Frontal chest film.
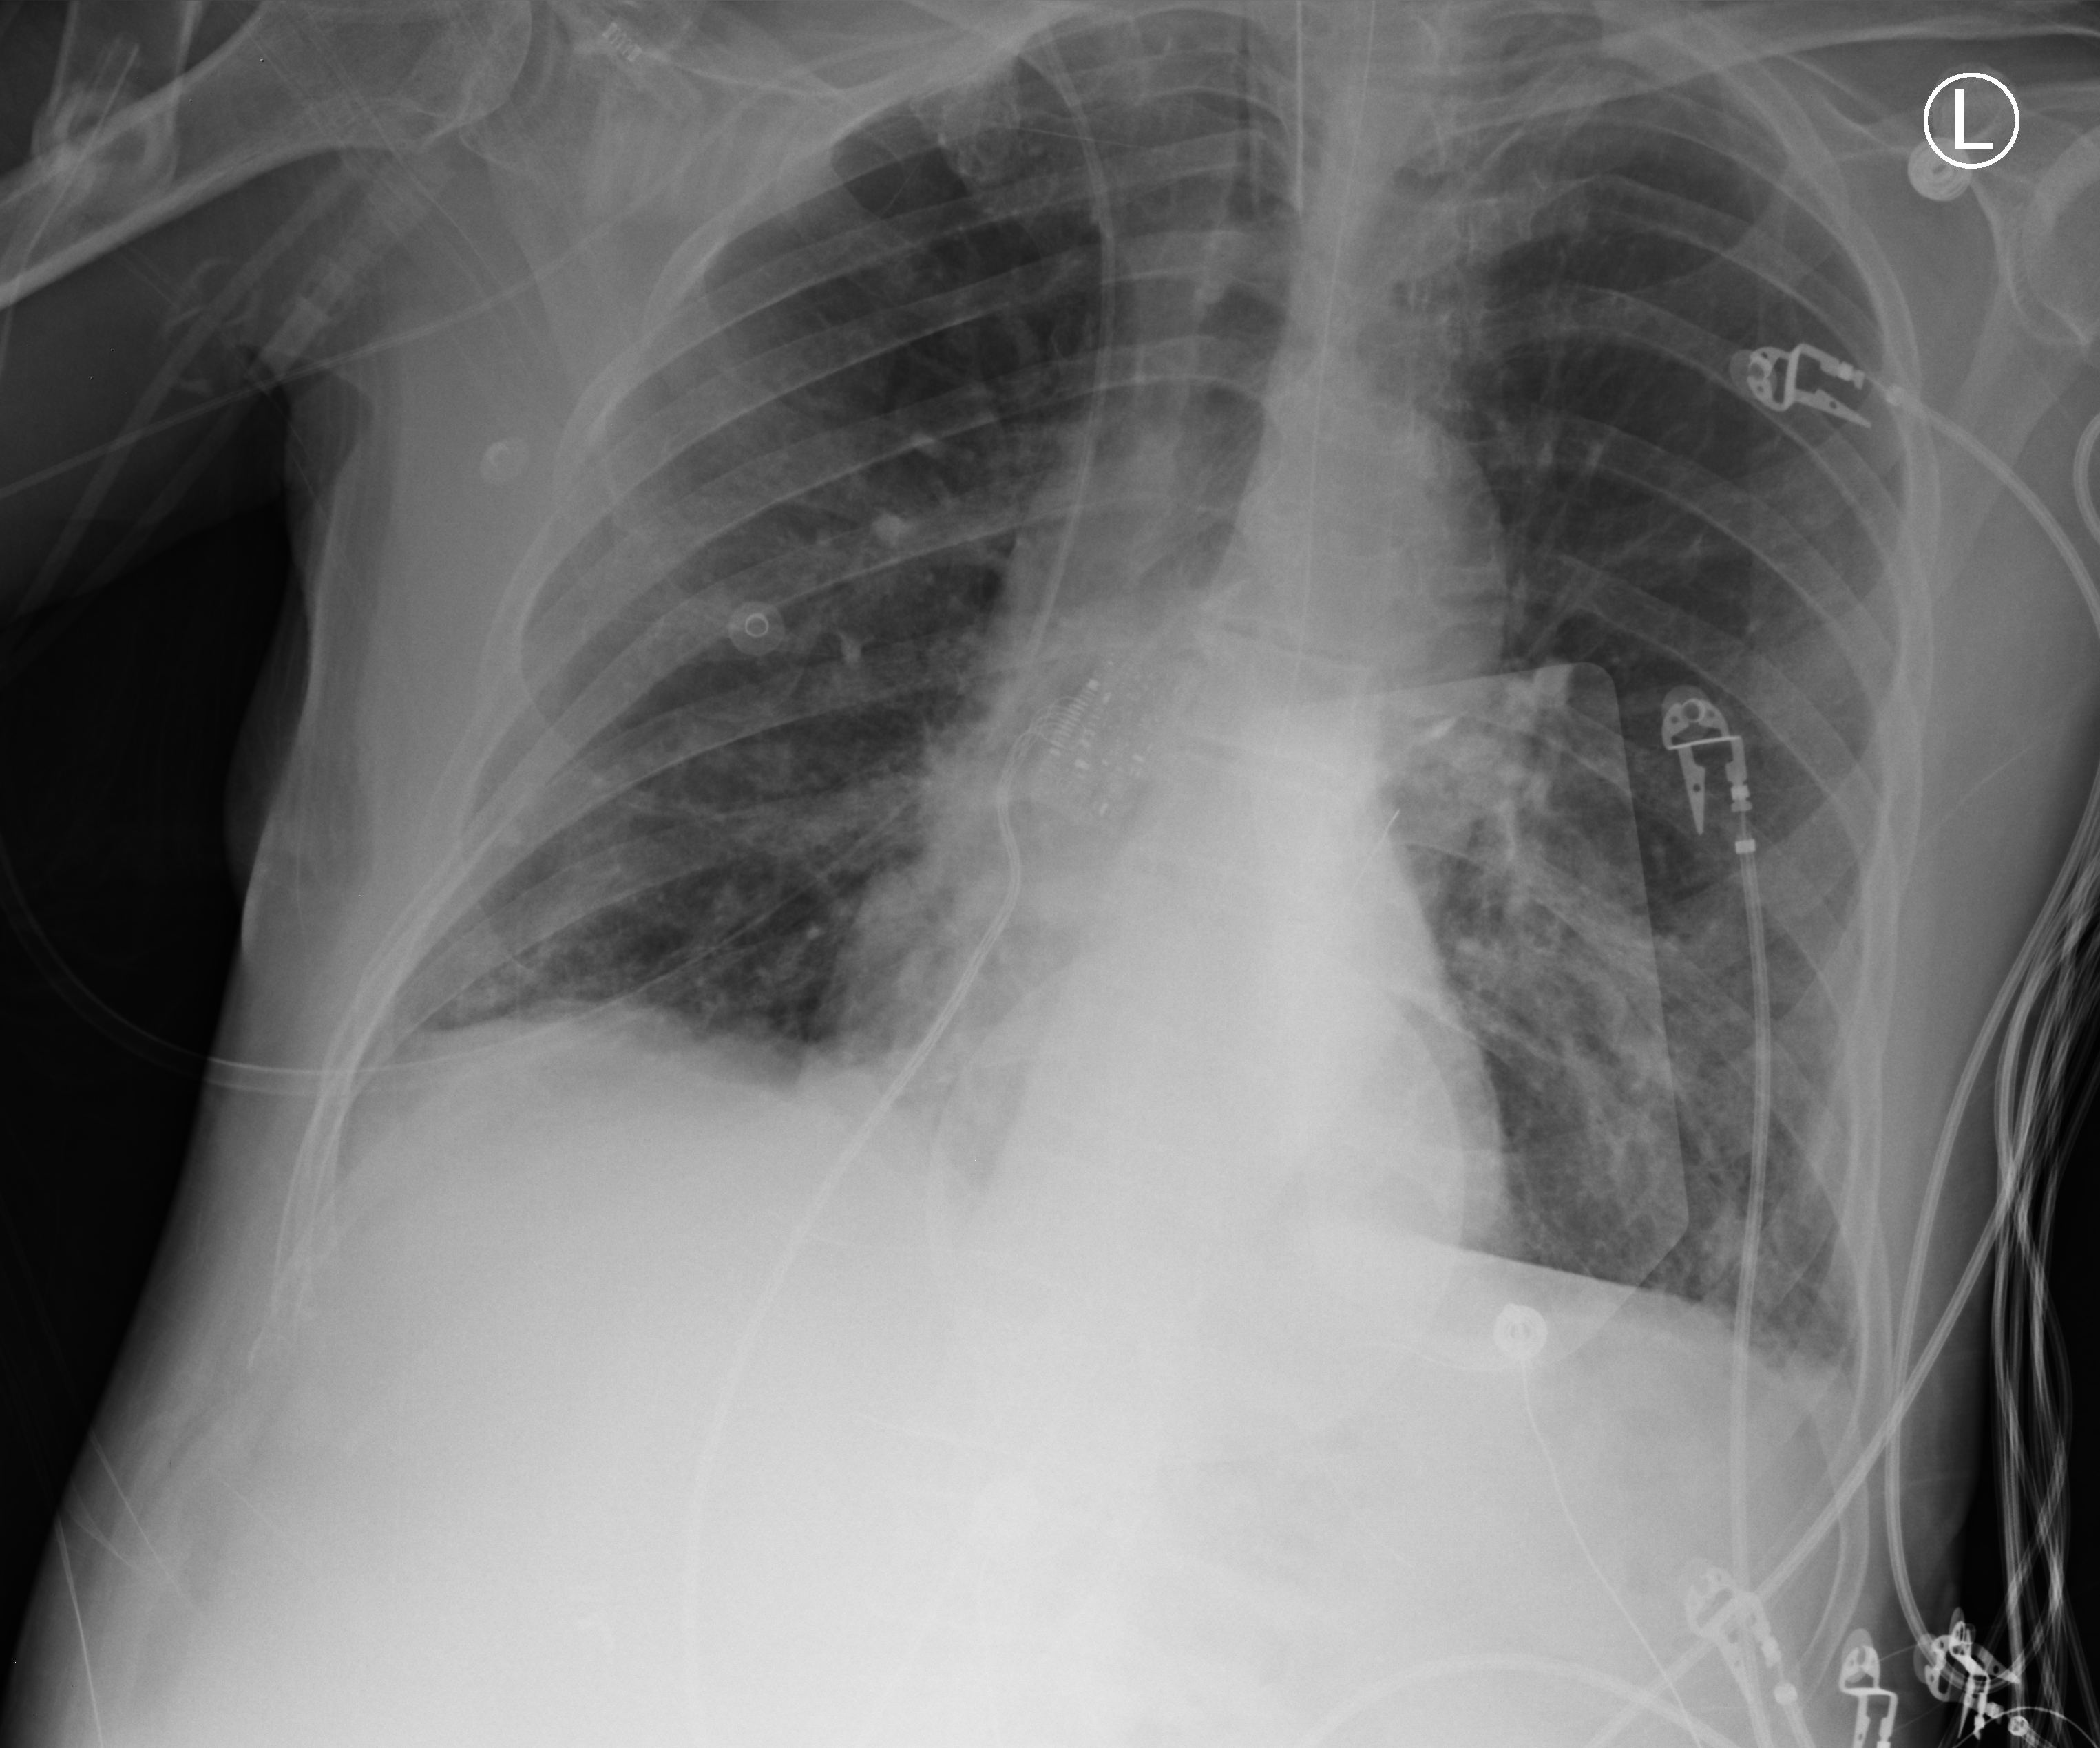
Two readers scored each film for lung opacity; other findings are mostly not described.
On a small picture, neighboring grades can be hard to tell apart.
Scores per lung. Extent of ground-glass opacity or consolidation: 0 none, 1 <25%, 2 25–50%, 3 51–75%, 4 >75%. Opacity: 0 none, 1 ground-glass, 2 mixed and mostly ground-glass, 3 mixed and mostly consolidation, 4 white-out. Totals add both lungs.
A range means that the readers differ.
Right lung extent 1, opacity 1; left lung extent 1, opacity 1–2. Mean totals: extent 2 of 8, opacity 2.5 of 8.